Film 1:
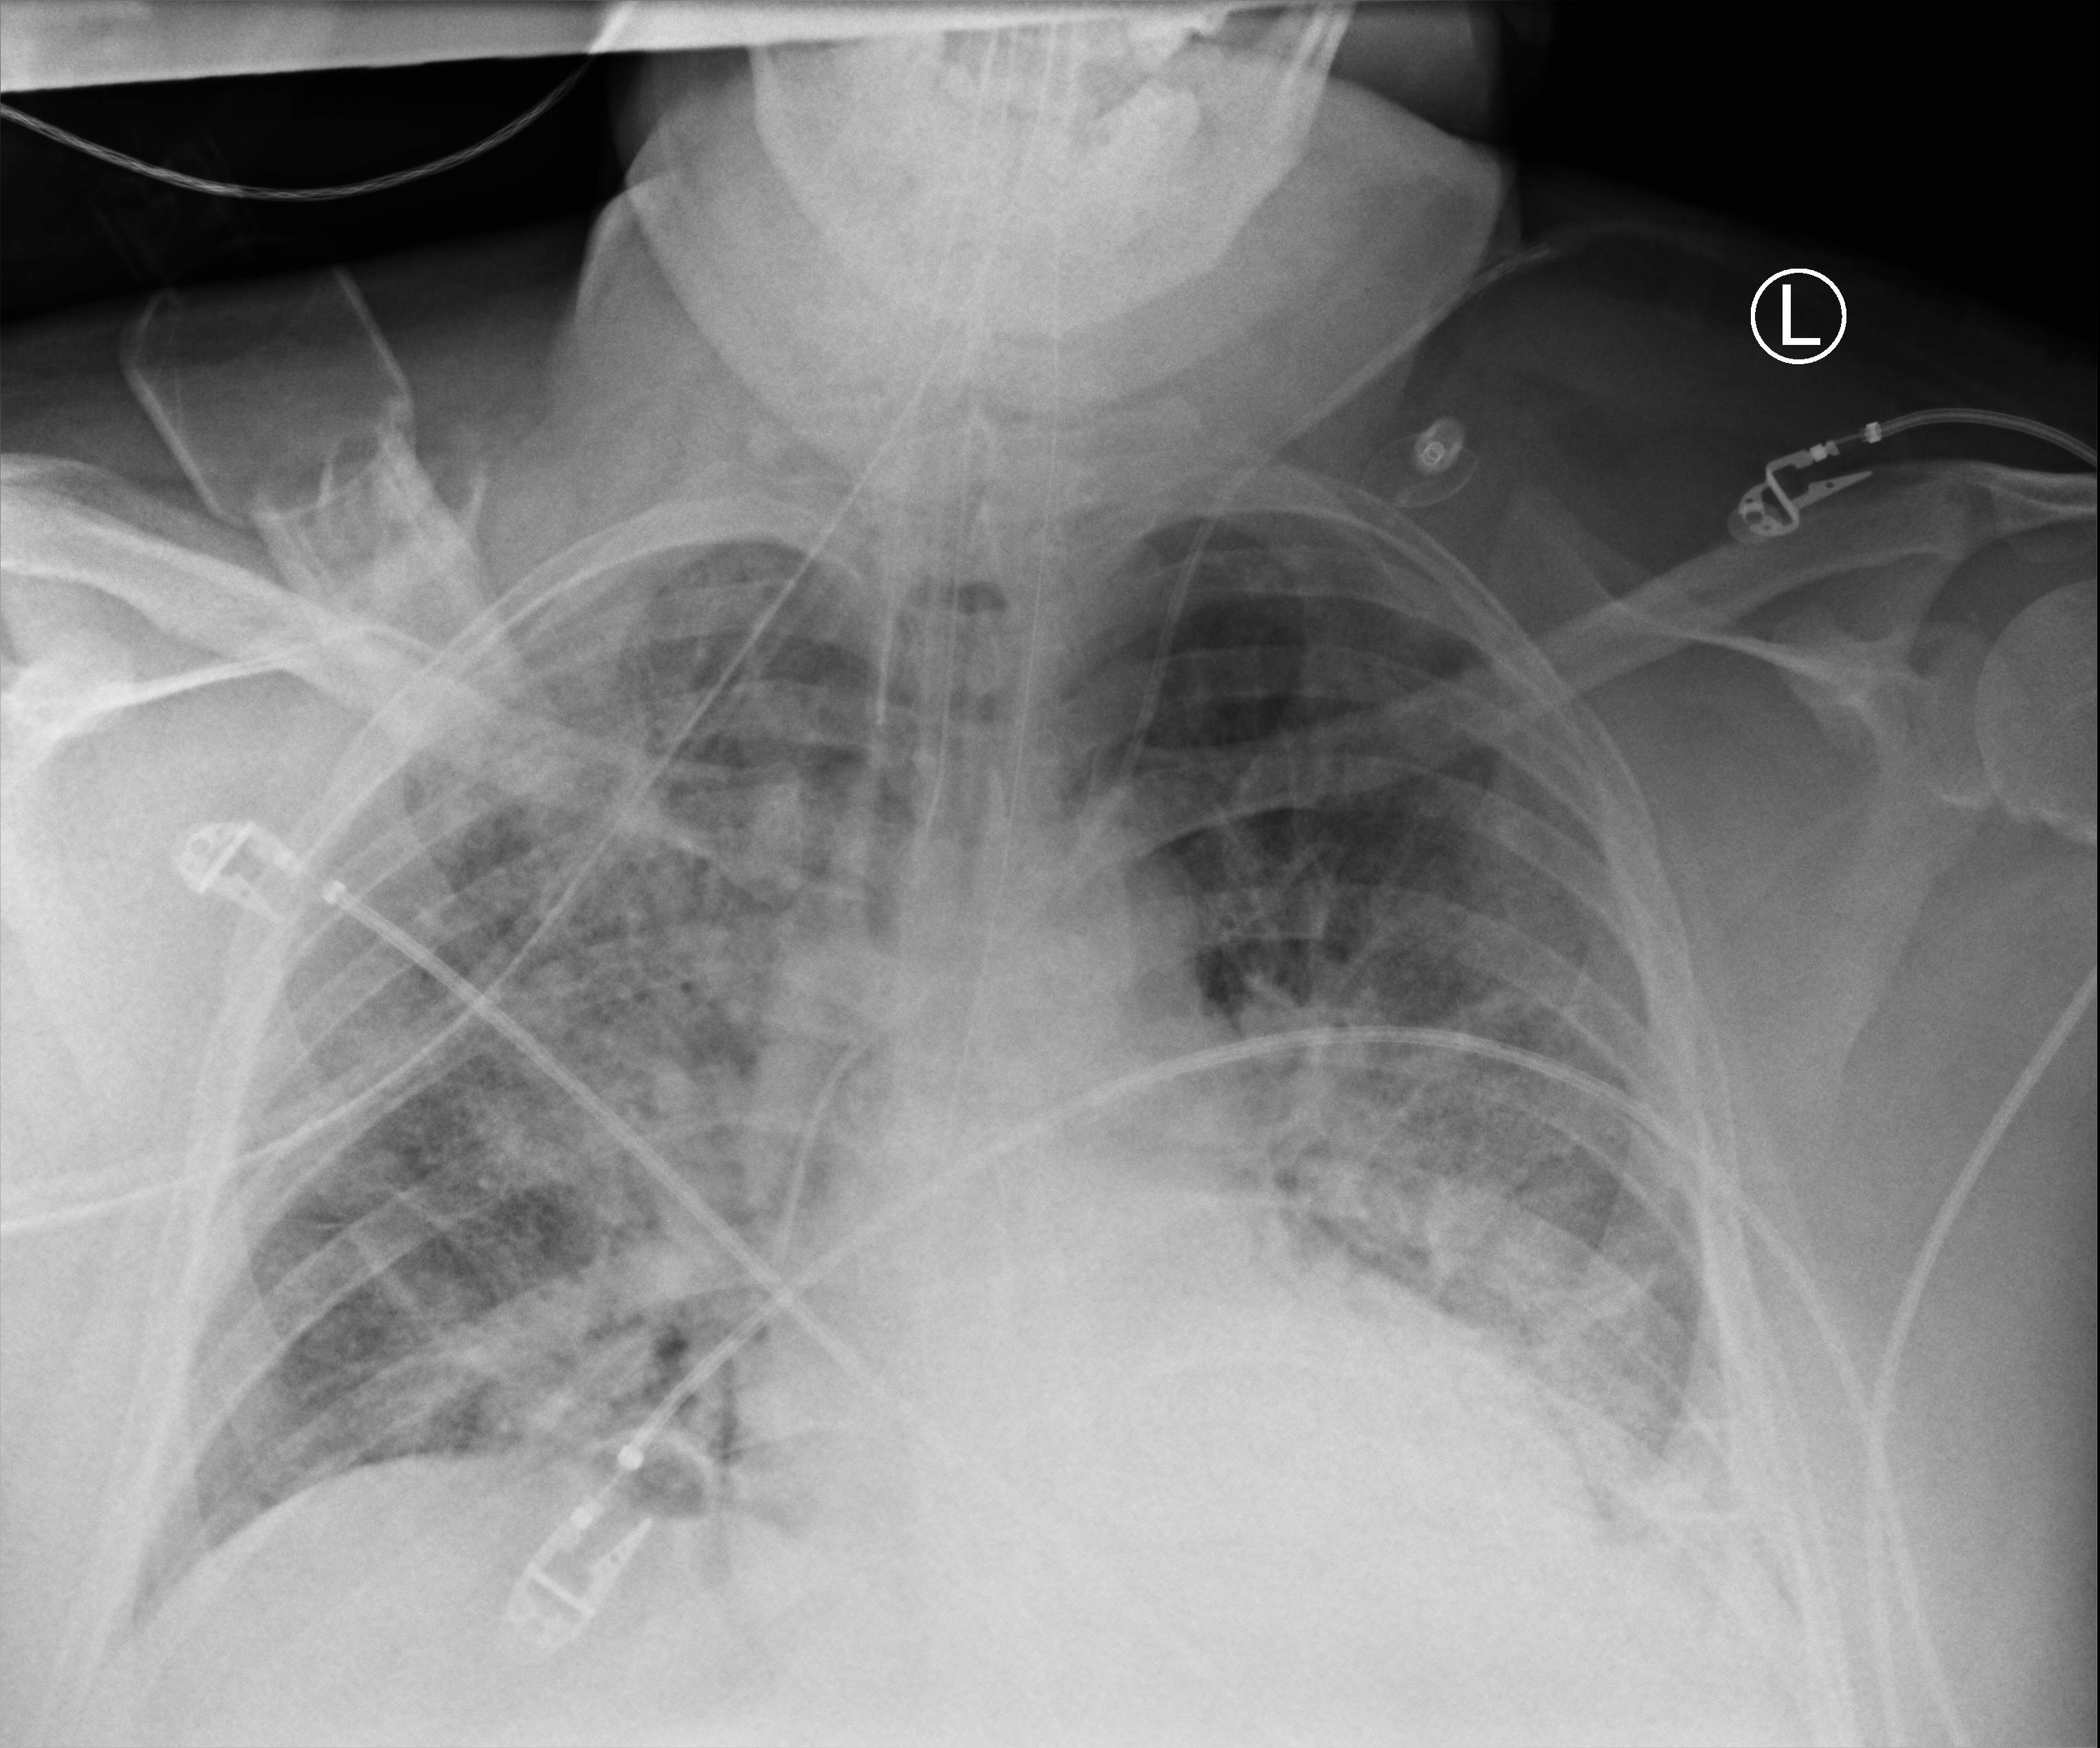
Frontal chest film.
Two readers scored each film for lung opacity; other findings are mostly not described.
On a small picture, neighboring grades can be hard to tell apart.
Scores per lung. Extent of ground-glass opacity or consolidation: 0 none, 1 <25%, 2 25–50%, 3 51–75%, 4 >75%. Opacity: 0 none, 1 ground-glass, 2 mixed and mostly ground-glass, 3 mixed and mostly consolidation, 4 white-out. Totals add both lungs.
Reader 1: extent right 3, left 2 (total 5); opacity right 1, left 2 (total 3).
Reader 2: extent right 4, left 3 (total 7); opacity right 2, left 2 (total 4).
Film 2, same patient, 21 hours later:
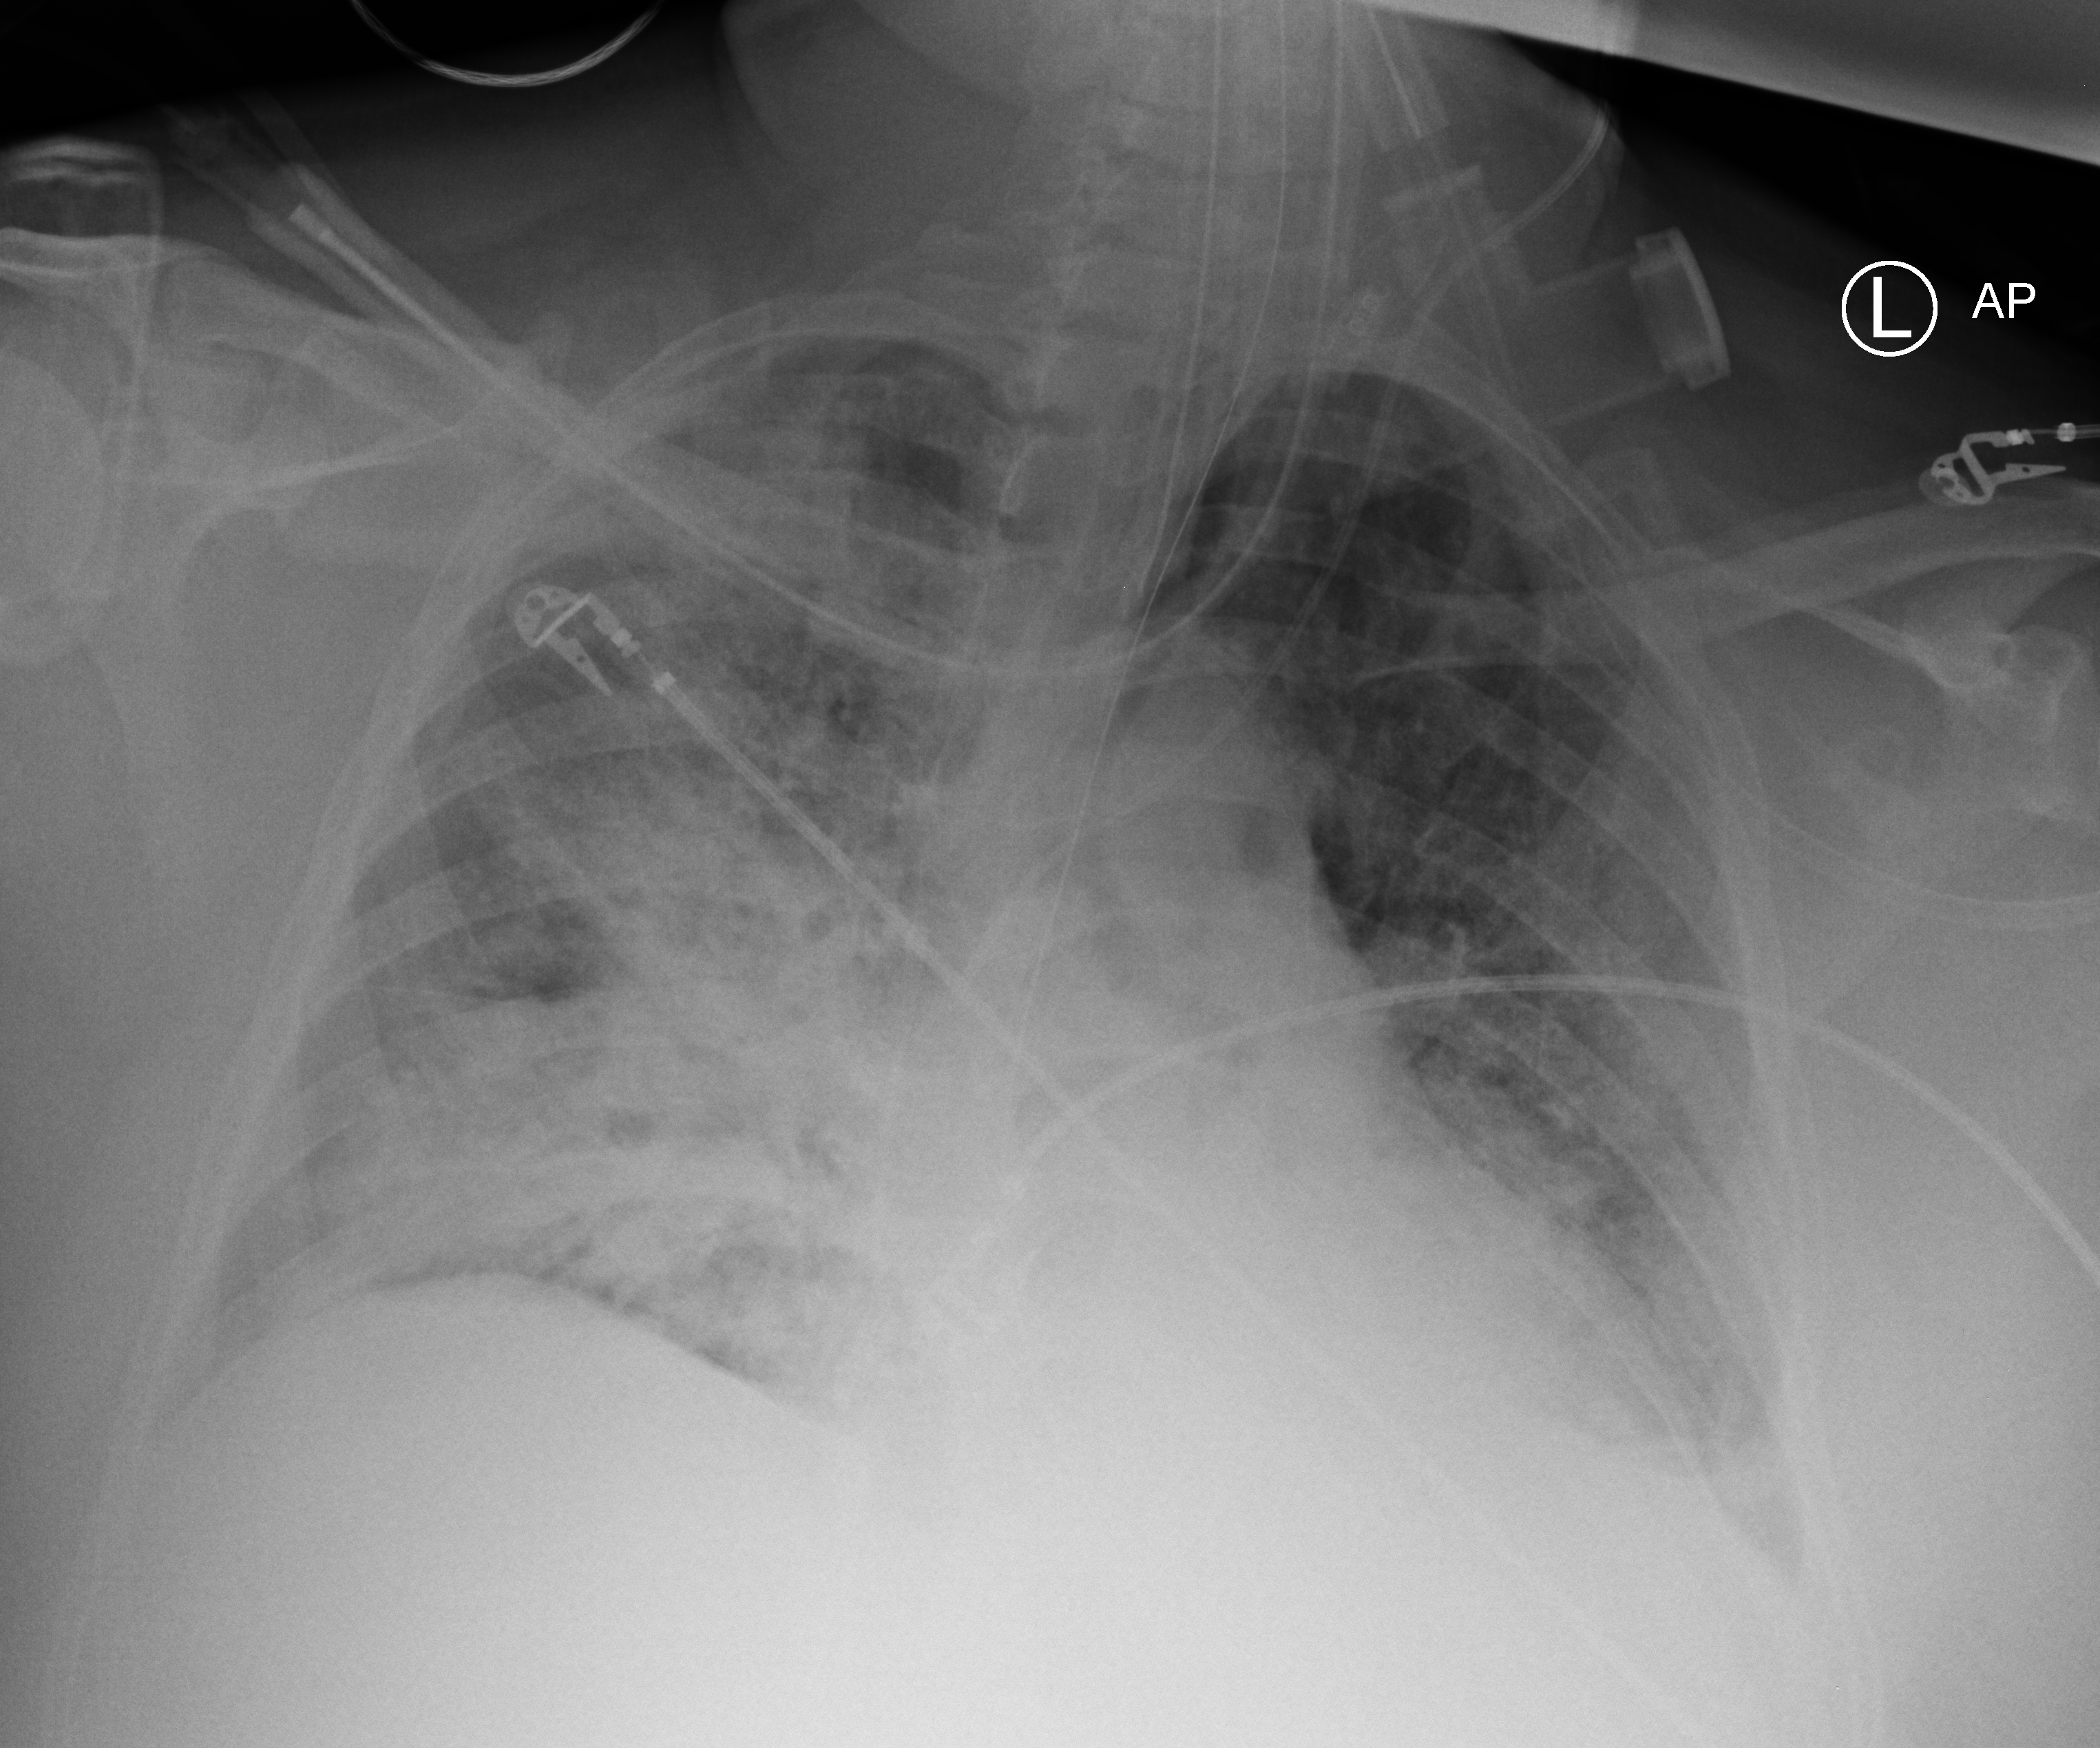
Reader 1: extent right 4, left 2 (total 6); opacity right 3, left 2 (total 5).
Reader 2: extent right 4, left 3 (total 7); opacity right 3, left 2 (total 5).
Mean total extent rose from 6 of 8 on the first film to 6.5 on the last.